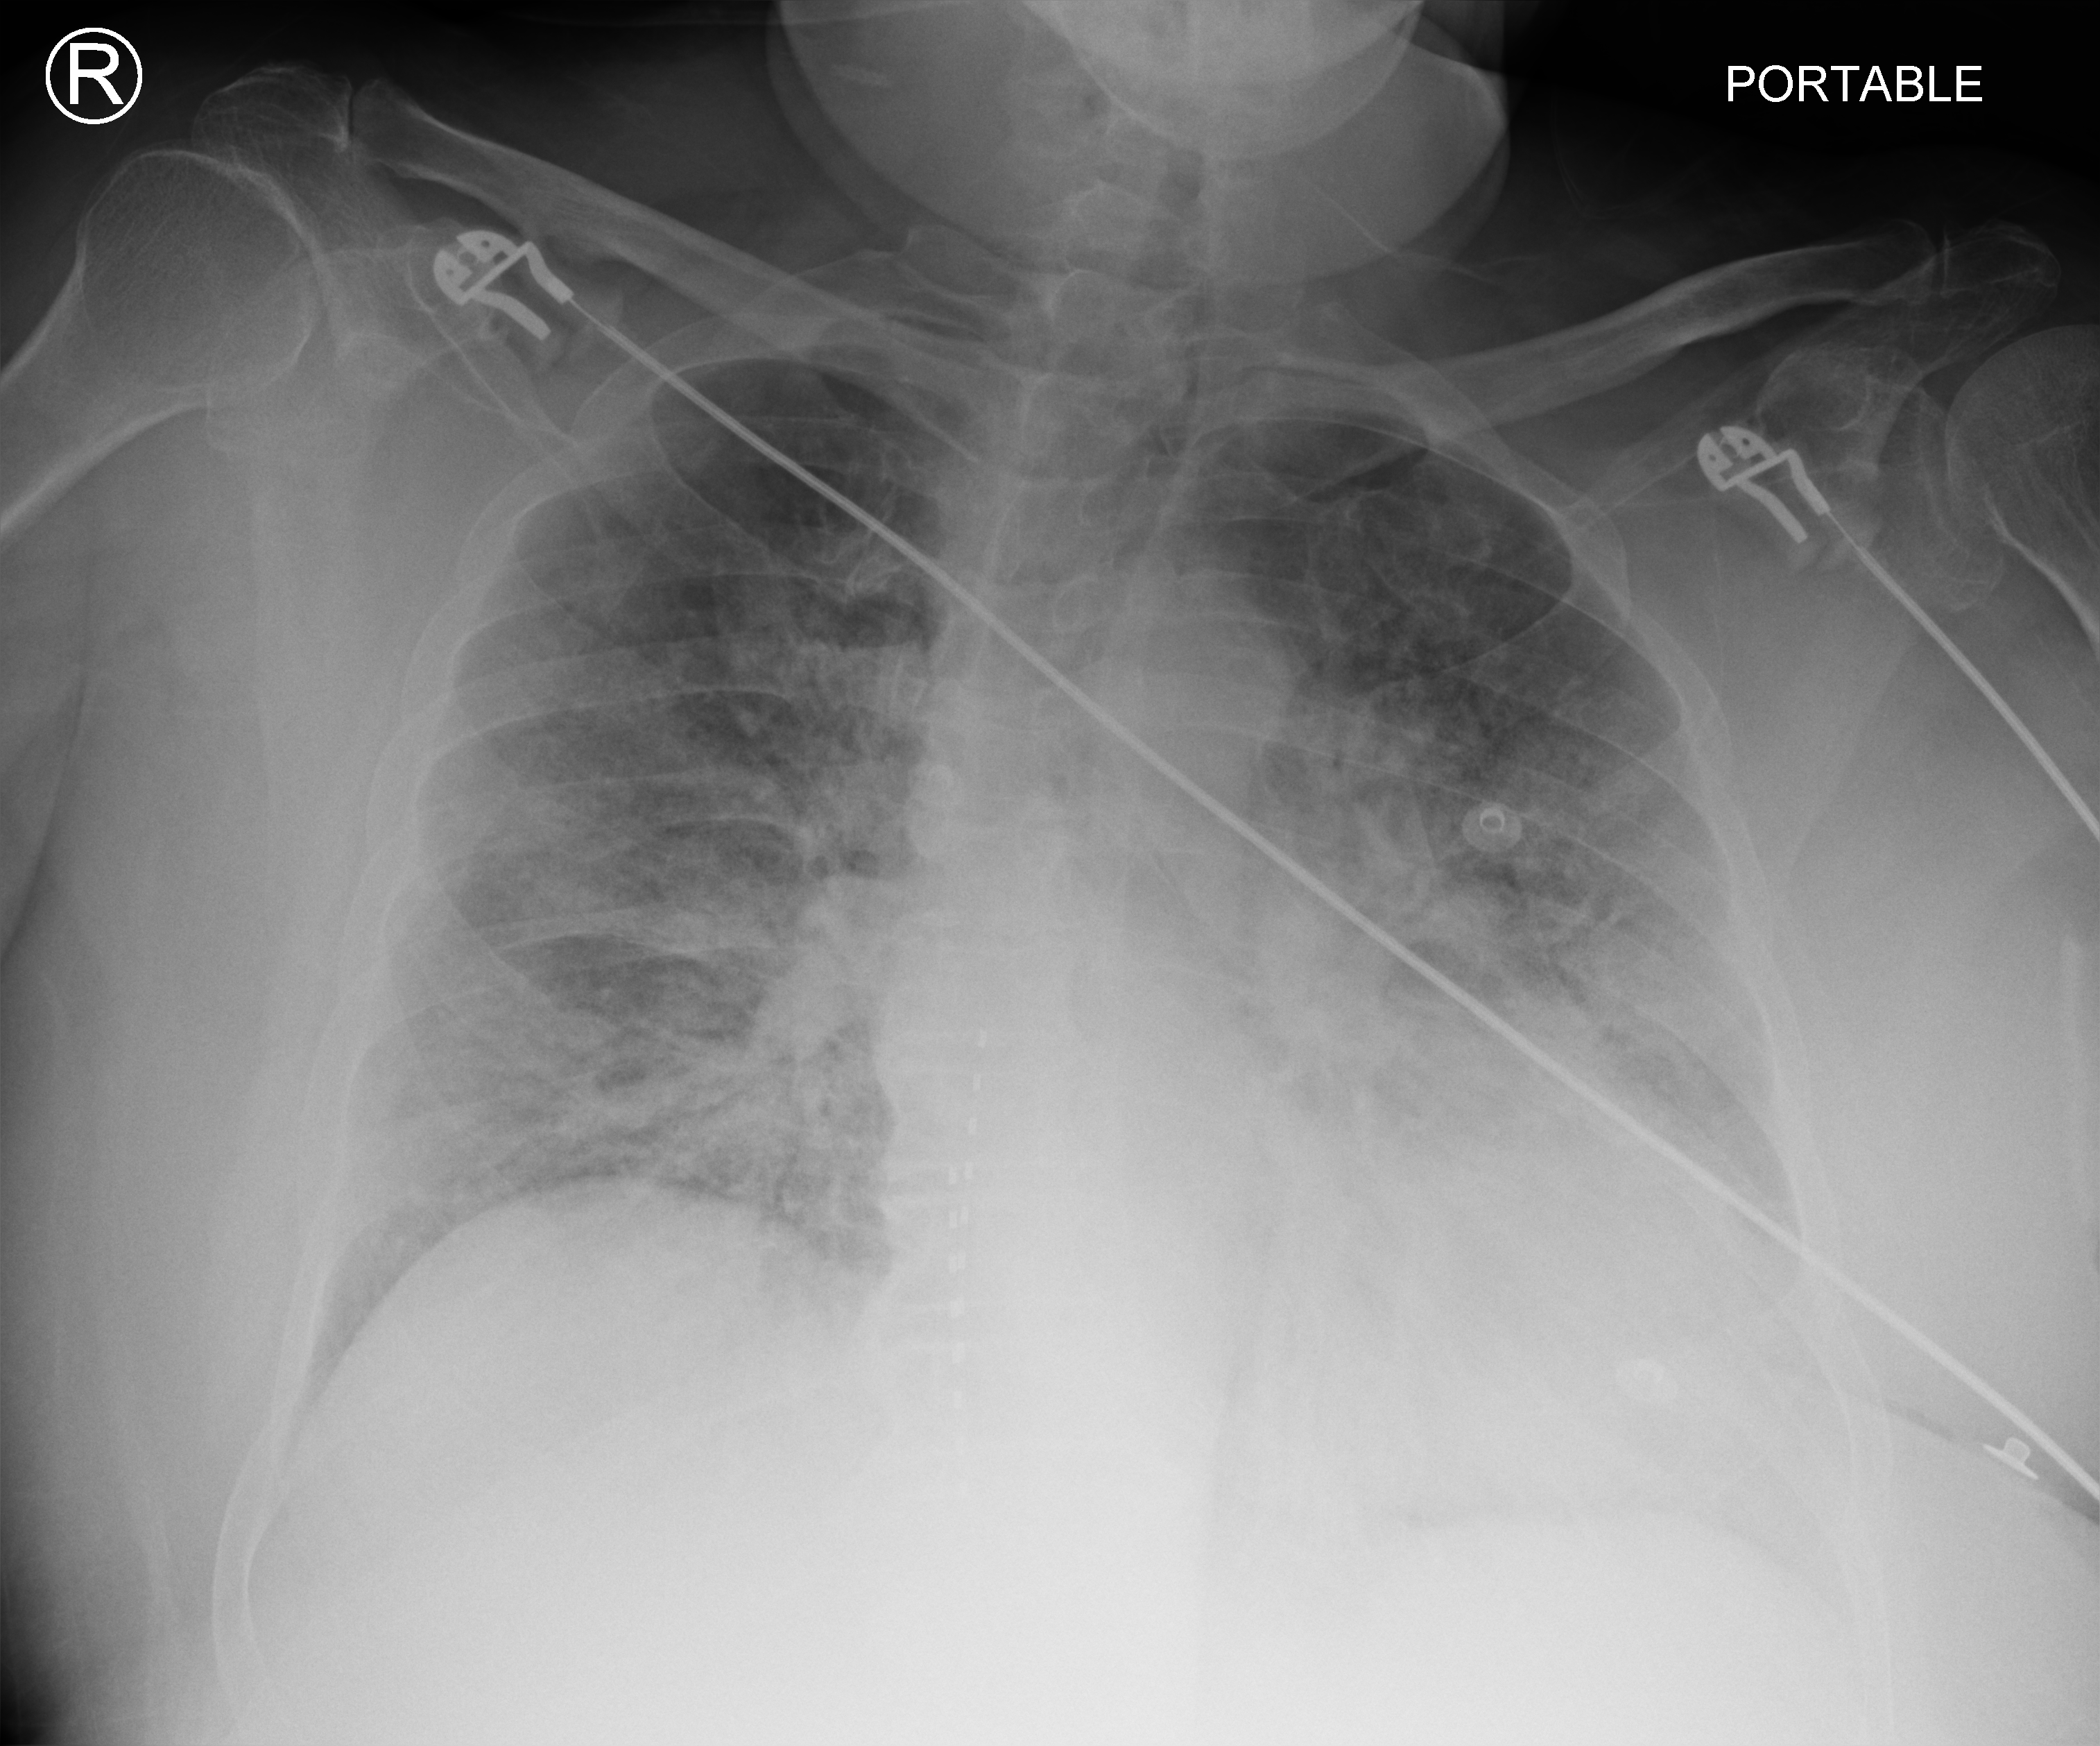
Frontal chest film.
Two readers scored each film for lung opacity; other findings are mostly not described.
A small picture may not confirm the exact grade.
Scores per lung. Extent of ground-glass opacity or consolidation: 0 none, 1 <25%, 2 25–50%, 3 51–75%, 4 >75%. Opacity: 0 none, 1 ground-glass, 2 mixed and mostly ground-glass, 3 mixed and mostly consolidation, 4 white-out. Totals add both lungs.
Reader 1: extent right 3, left 3 (total 6); opacity right 1, left 2 (total 3).
Reader 2: extent right 3, left 3 (total 6); opacity right 1, left 1 (total 2).